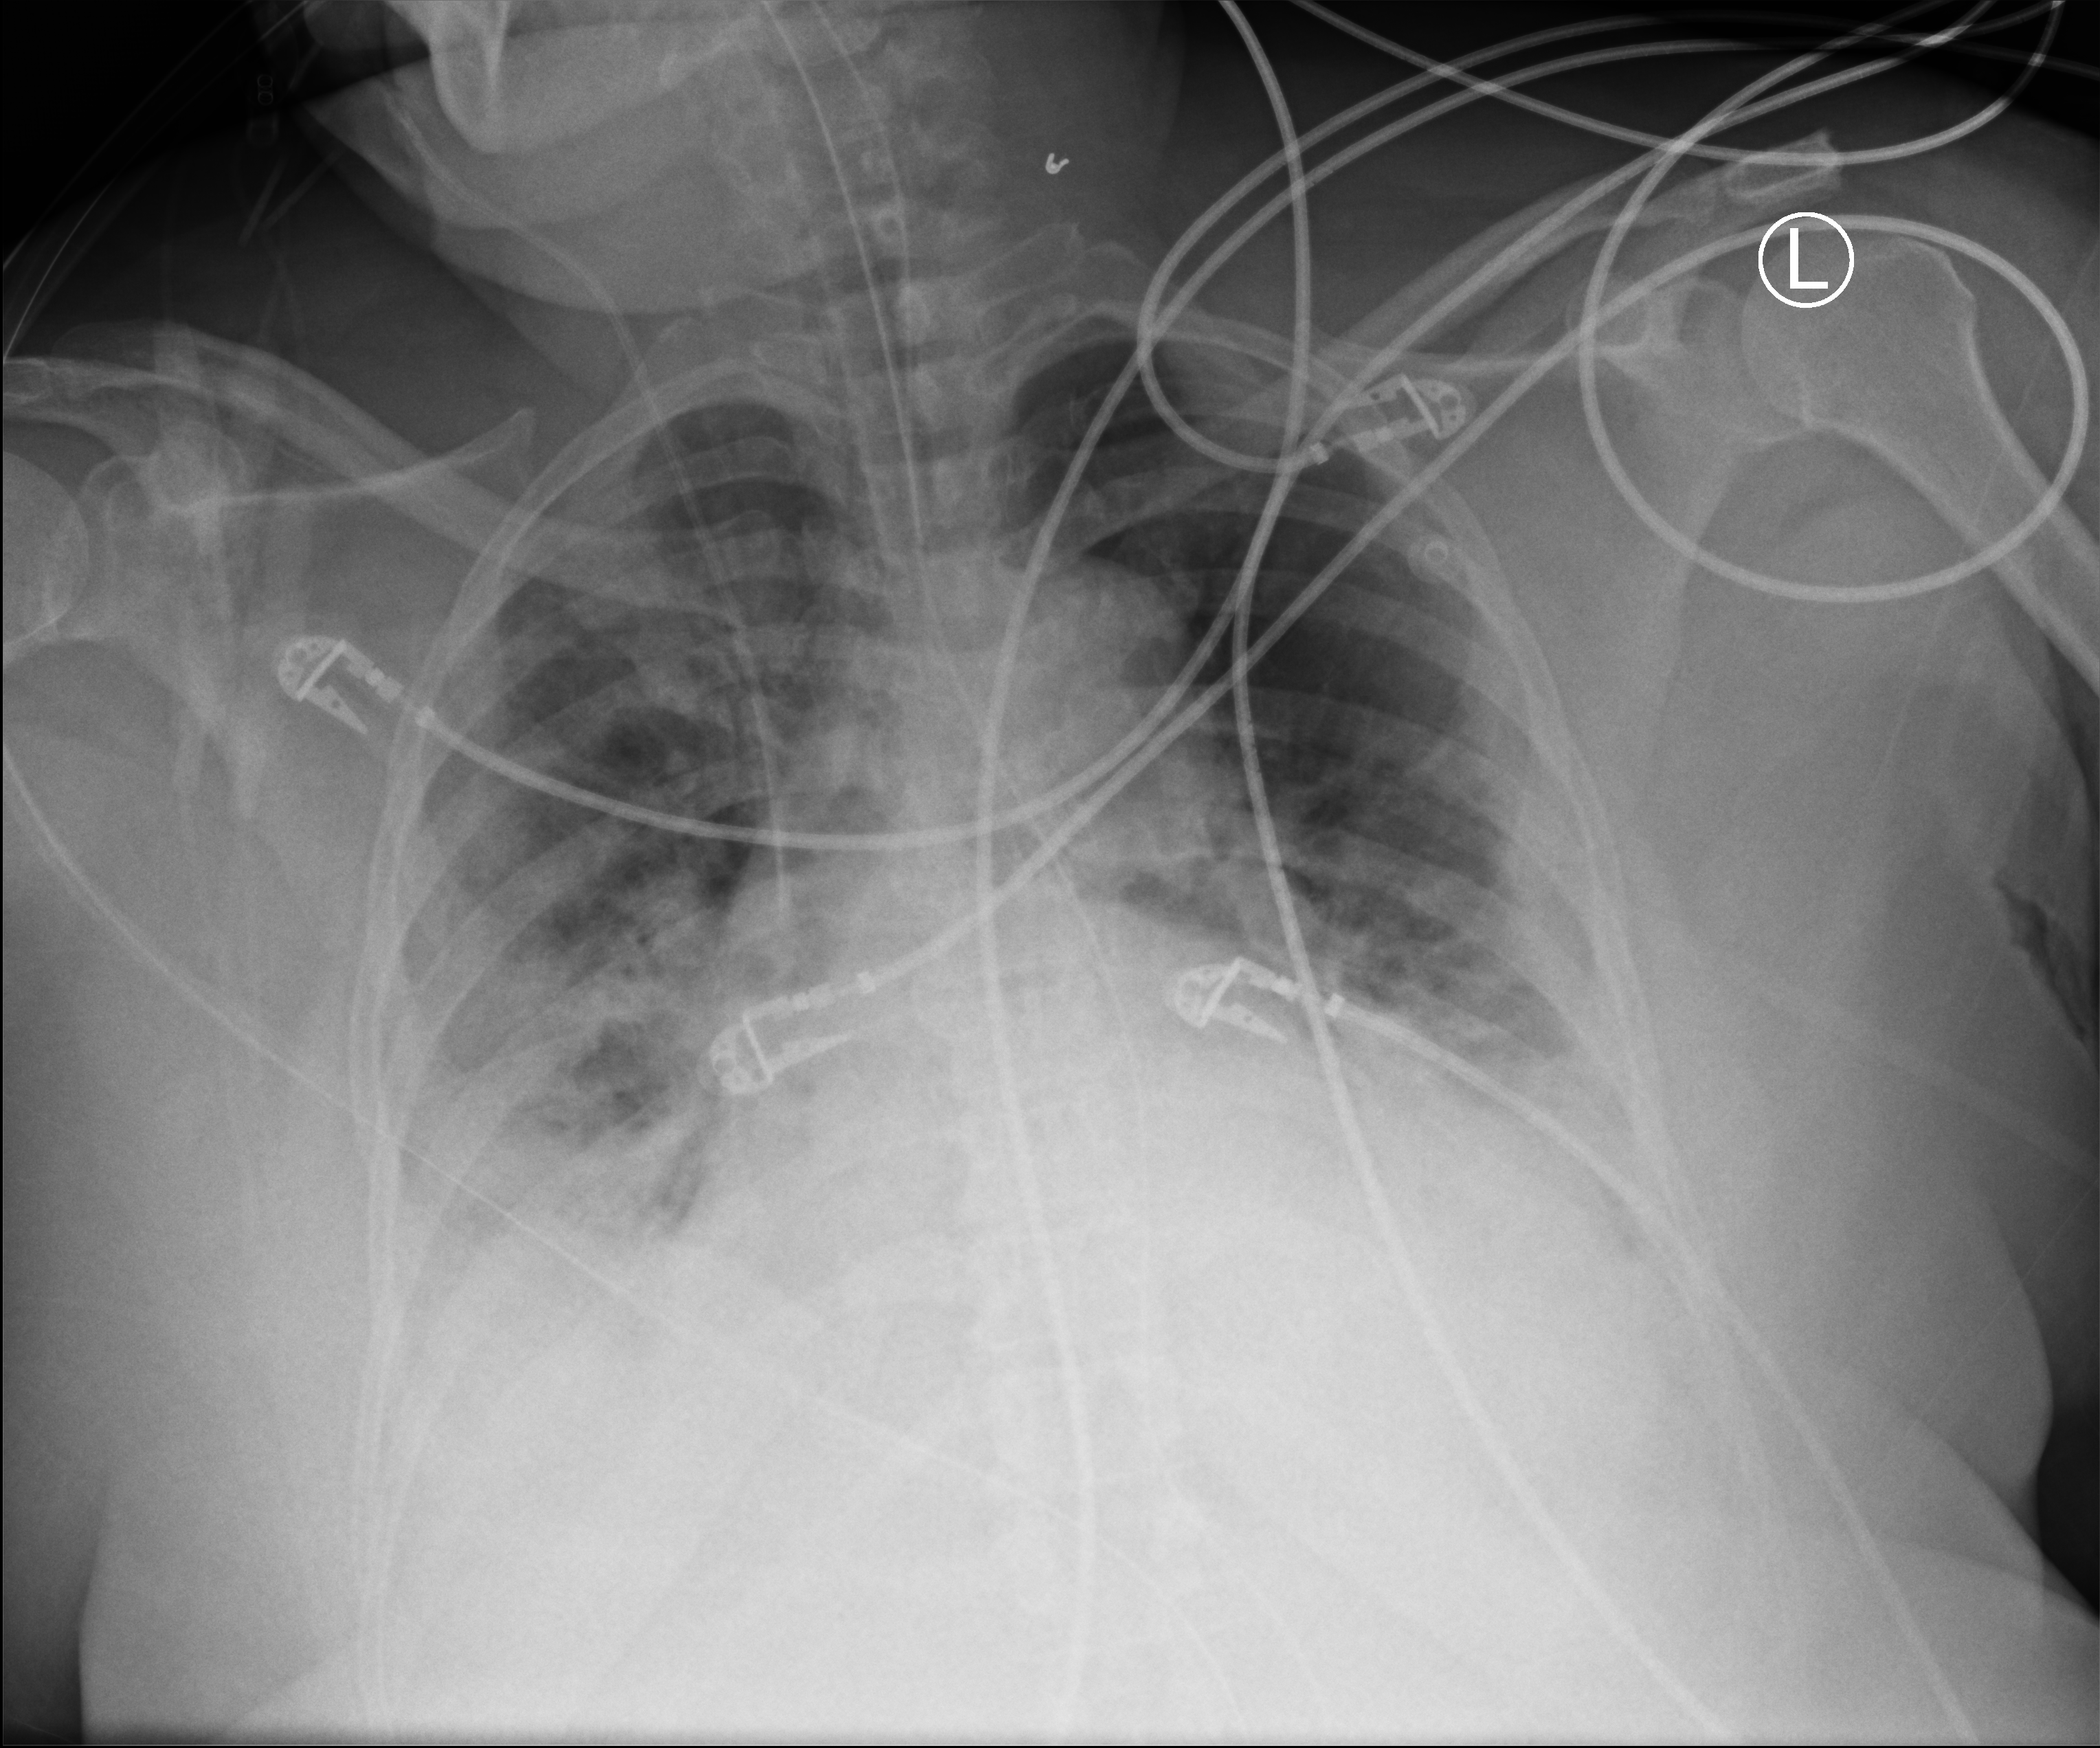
Frontal chest radiograph.
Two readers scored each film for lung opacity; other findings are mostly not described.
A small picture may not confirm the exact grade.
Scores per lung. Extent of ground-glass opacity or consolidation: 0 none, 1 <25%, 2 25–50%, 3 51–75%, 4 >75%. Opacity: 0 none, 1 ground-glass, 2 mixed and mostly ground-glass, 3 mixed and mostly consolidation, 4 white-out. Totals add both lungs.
Reader 1: extent right 3, left 1 (total 4); opacity right 2, left 2 (total 4).
Reader 2: extent right 3, left 2 (total 5); opacity right 3, left 3 (total 6).